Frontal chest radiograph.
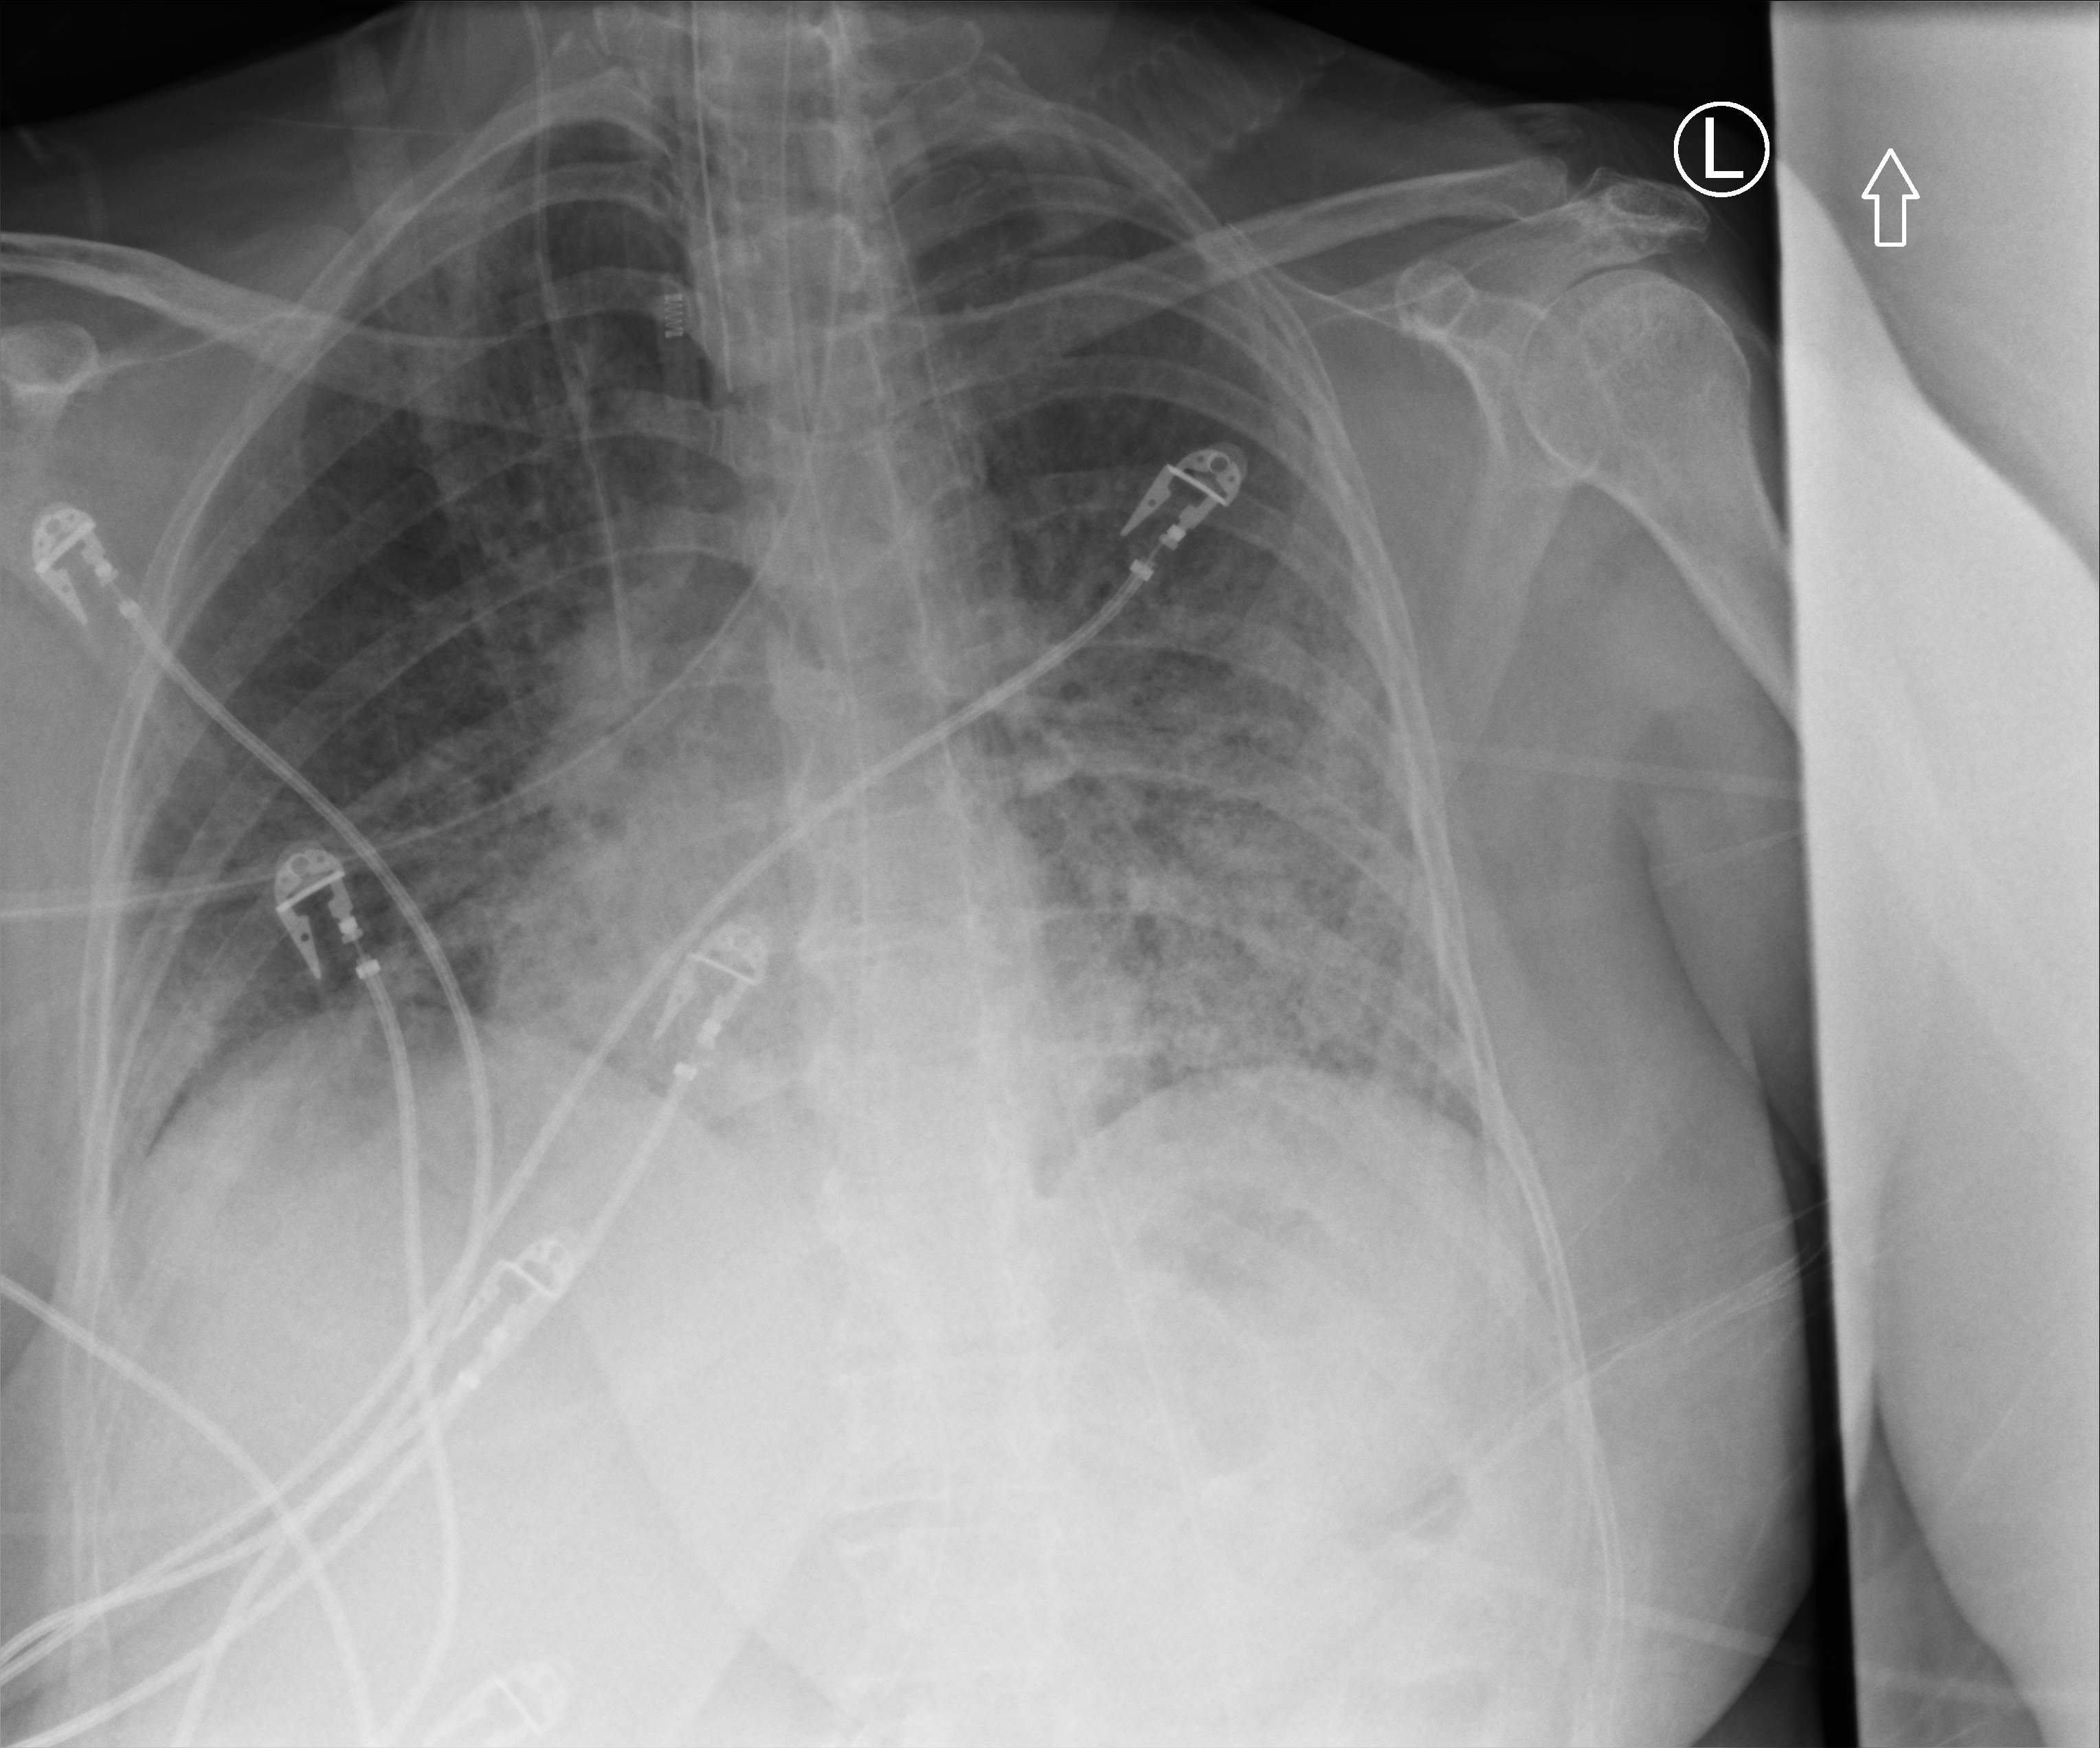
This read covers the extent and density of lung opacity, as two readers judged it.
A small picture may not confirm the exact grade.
Right lung: one reader saw ground-glass opacity, involving 51–75%; the other saw mixed opacity, mostly ground-glass, involving 25–50%. Left lung: one reader saw mixed opacity, mostly ground-glass, involving 25–50%; the other saw mixed opacity, mostly consolidation, involving 25–50%.